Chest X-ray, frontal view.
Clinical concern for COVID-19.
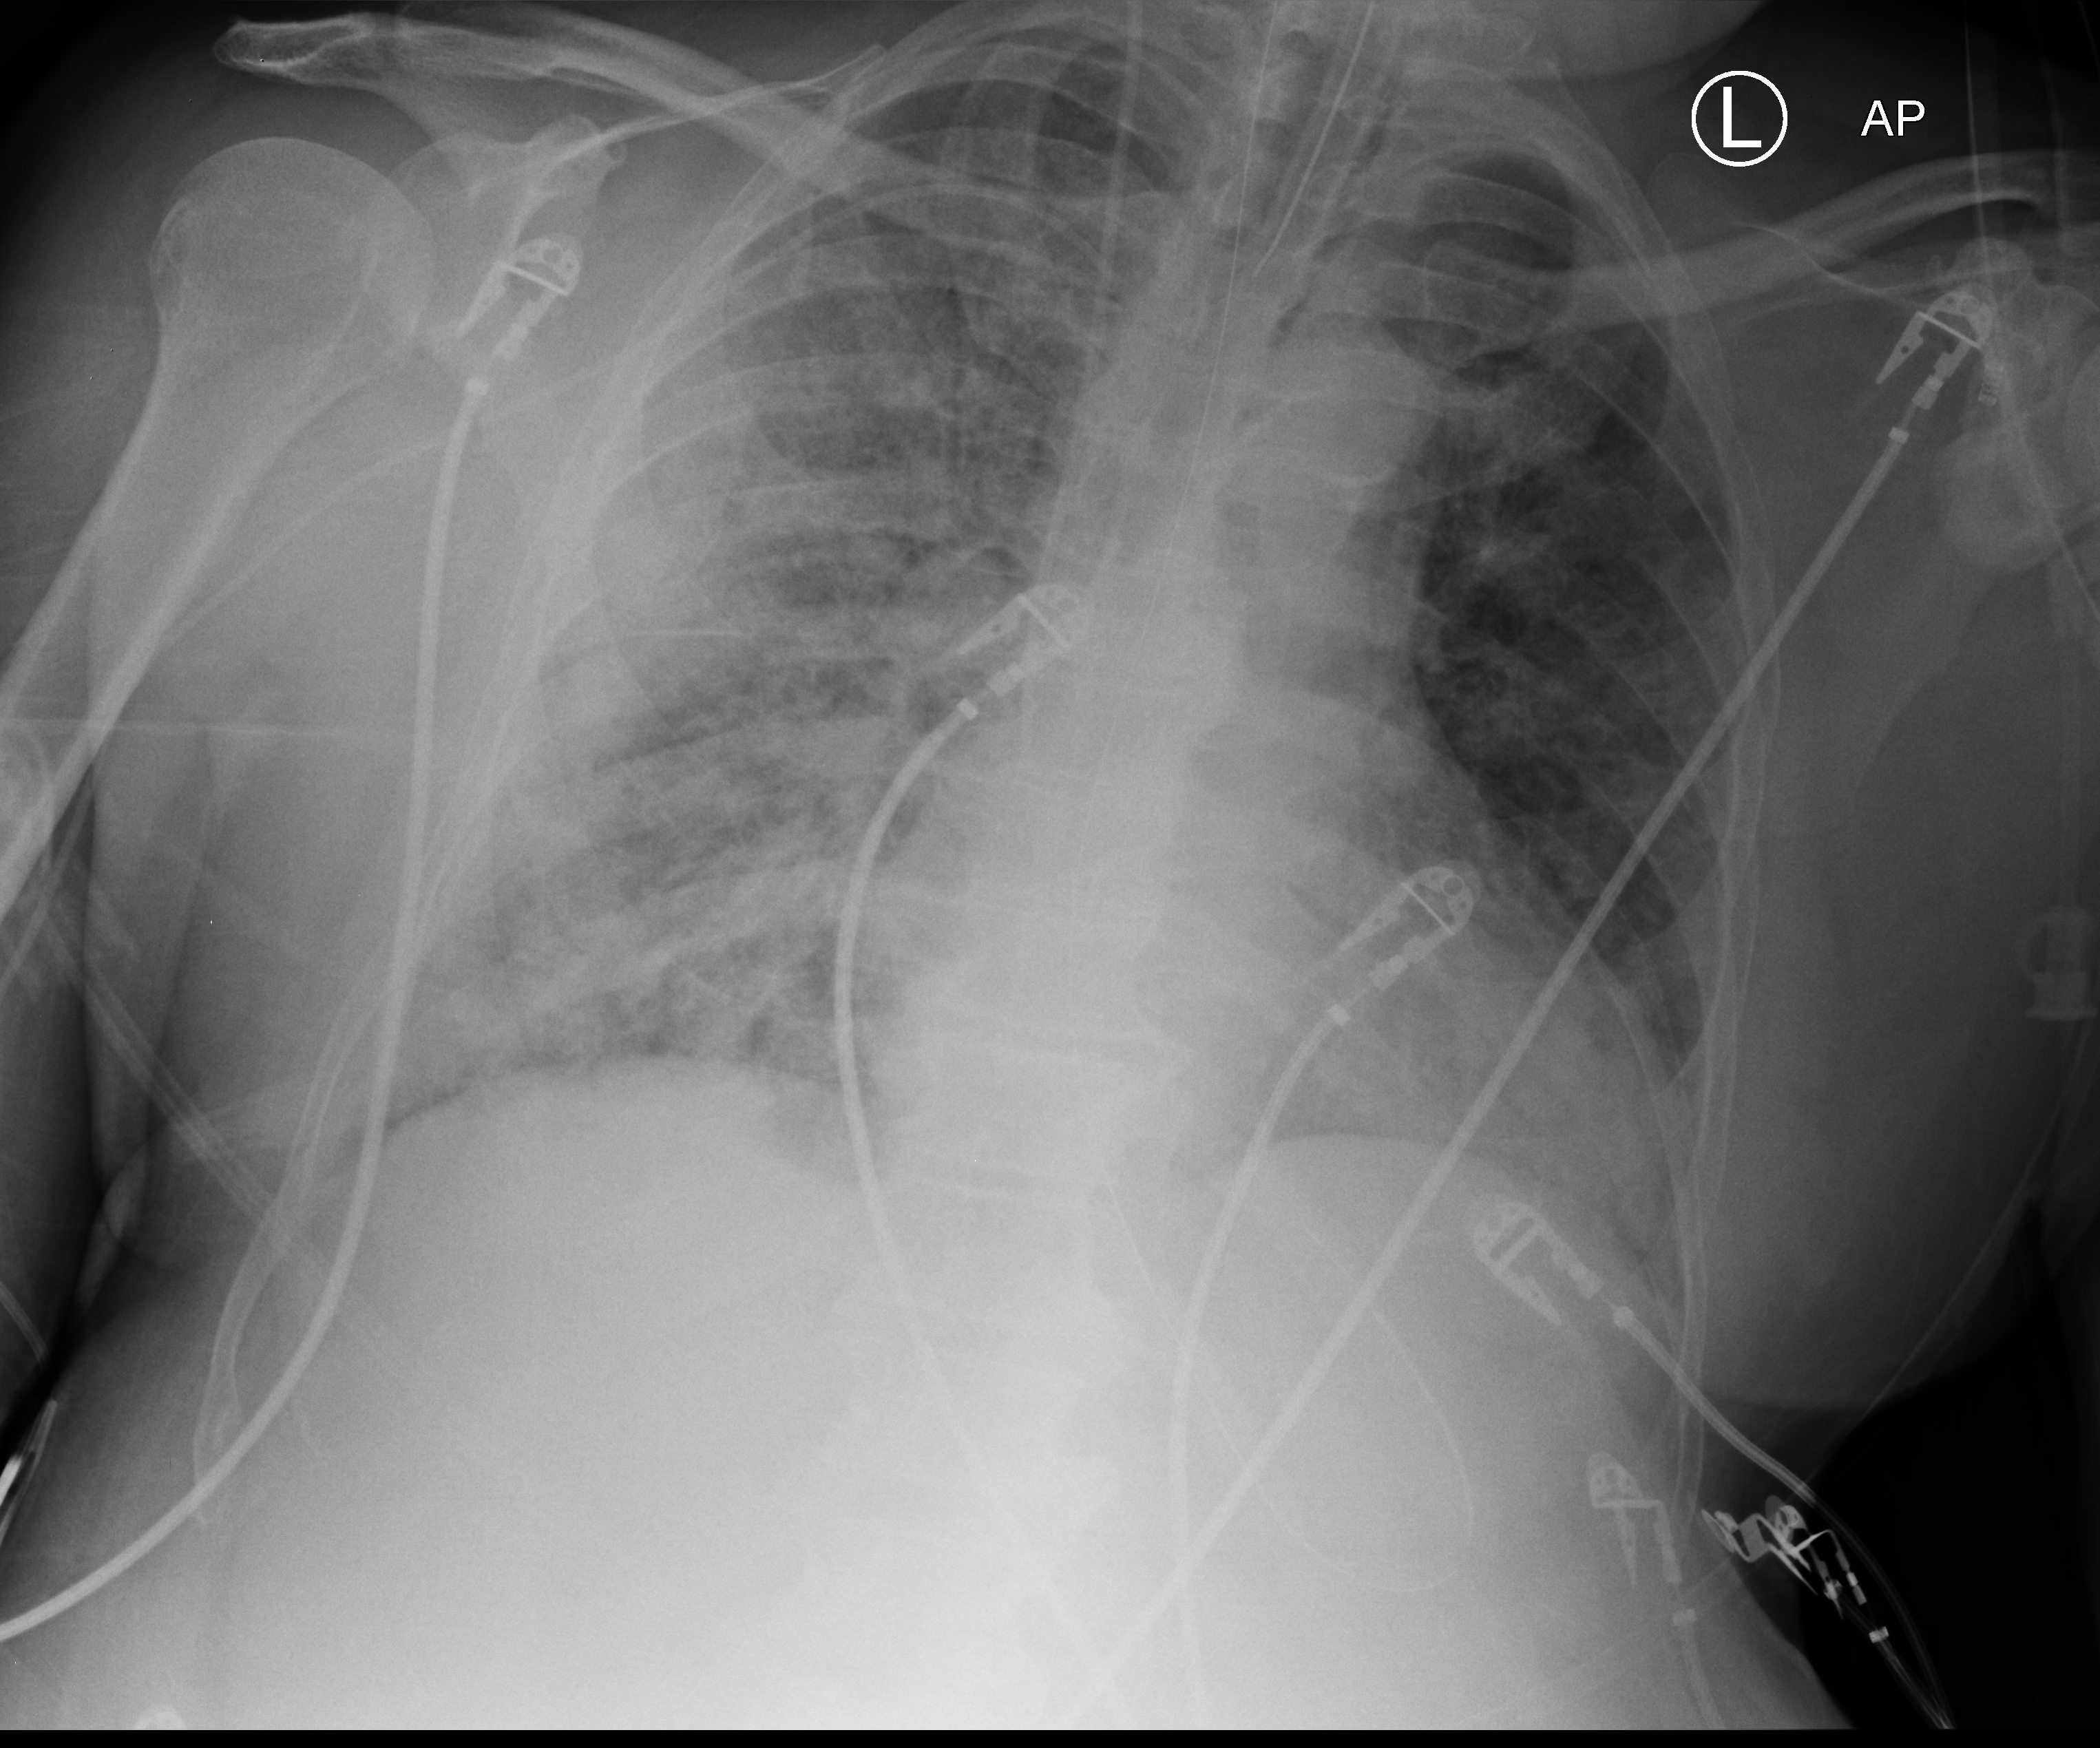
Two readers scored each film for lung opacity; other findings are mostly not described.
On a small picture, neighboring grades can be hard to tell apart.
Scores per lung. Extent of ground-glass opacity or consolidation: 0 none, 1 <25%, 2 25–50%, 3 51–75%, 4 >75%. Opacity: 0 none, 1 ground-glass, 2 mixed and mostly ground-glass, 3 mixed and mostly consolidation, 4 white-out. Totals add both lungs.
Reader 1: extent right 4, left 3 (total 7); opacity right 2, left 2 (total 4).
Reader 2: extent right 4, left 2 (total 6); opacity right 2, left 1 (total 3).